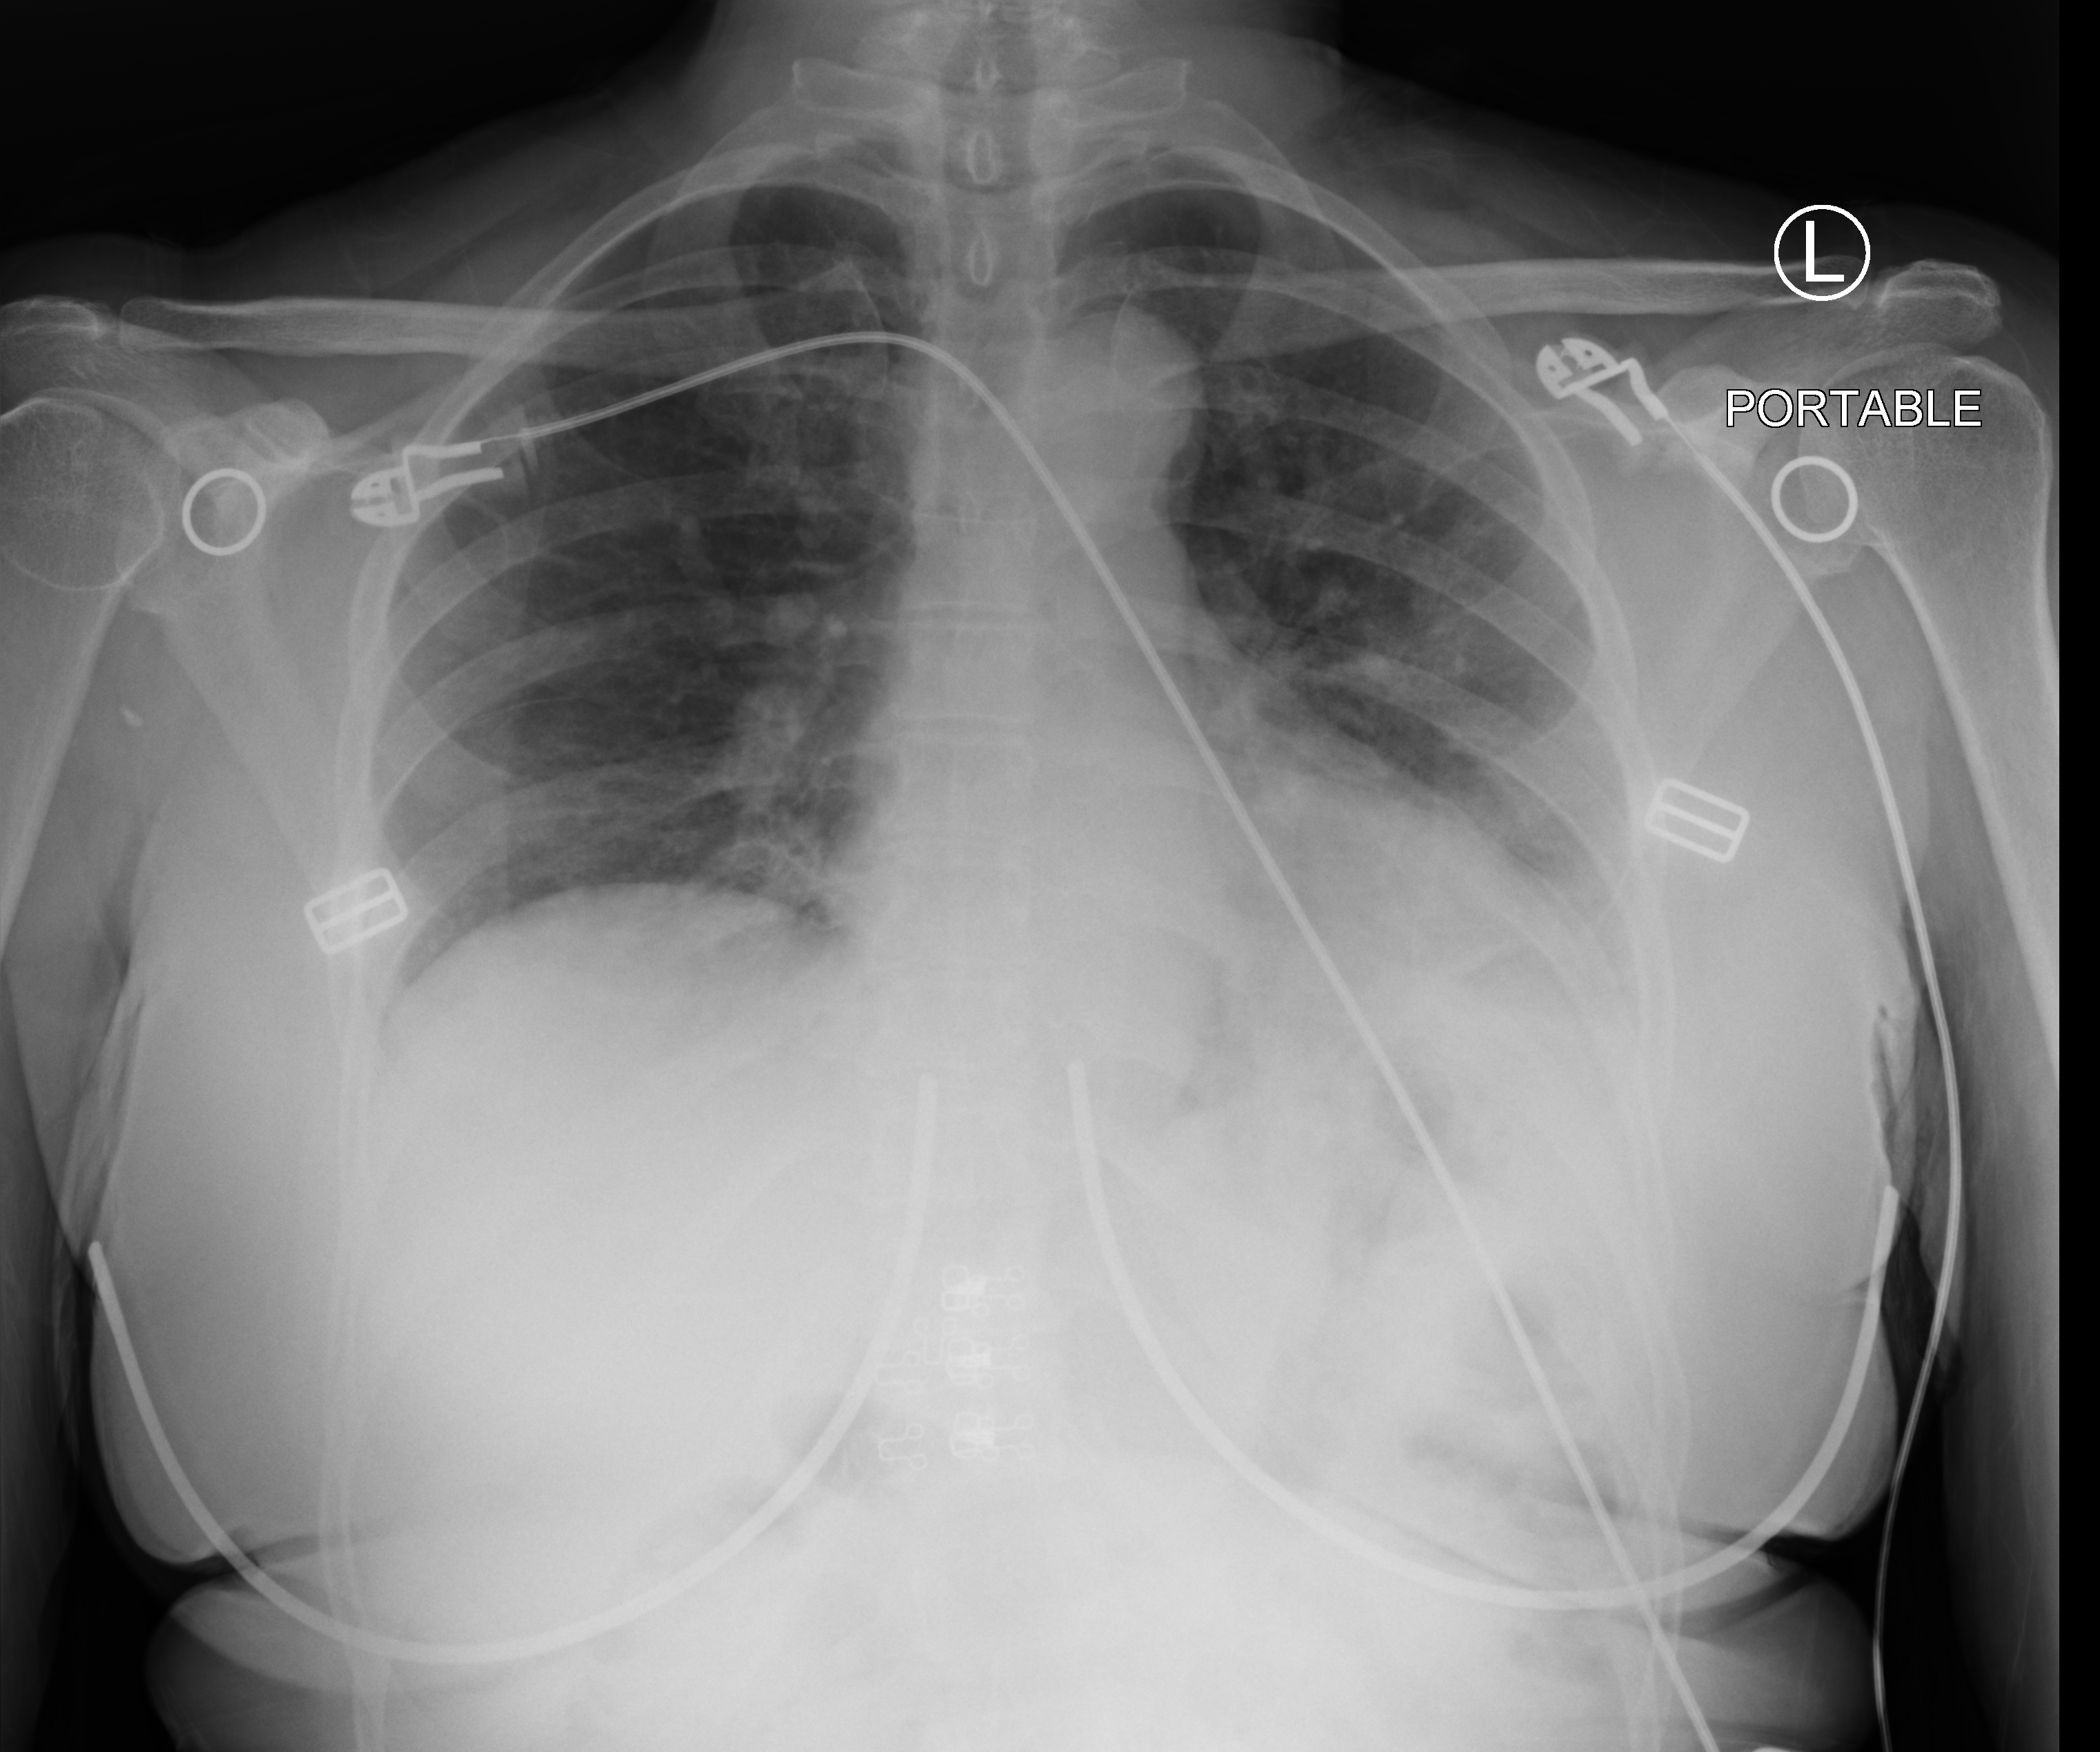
Chest X-ray, frontal view.
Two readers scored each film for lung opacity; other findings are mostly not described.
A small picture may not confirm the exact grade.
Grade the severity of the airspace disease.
Right lung: clear to one reader; ground-glass opacity involving under 25% to the other. Left lung: one reader saw mixed opacity, mostly consolidation, involving 25–50%; the other saw mixed opacity, mostly ground-glass, involving 25–50%.